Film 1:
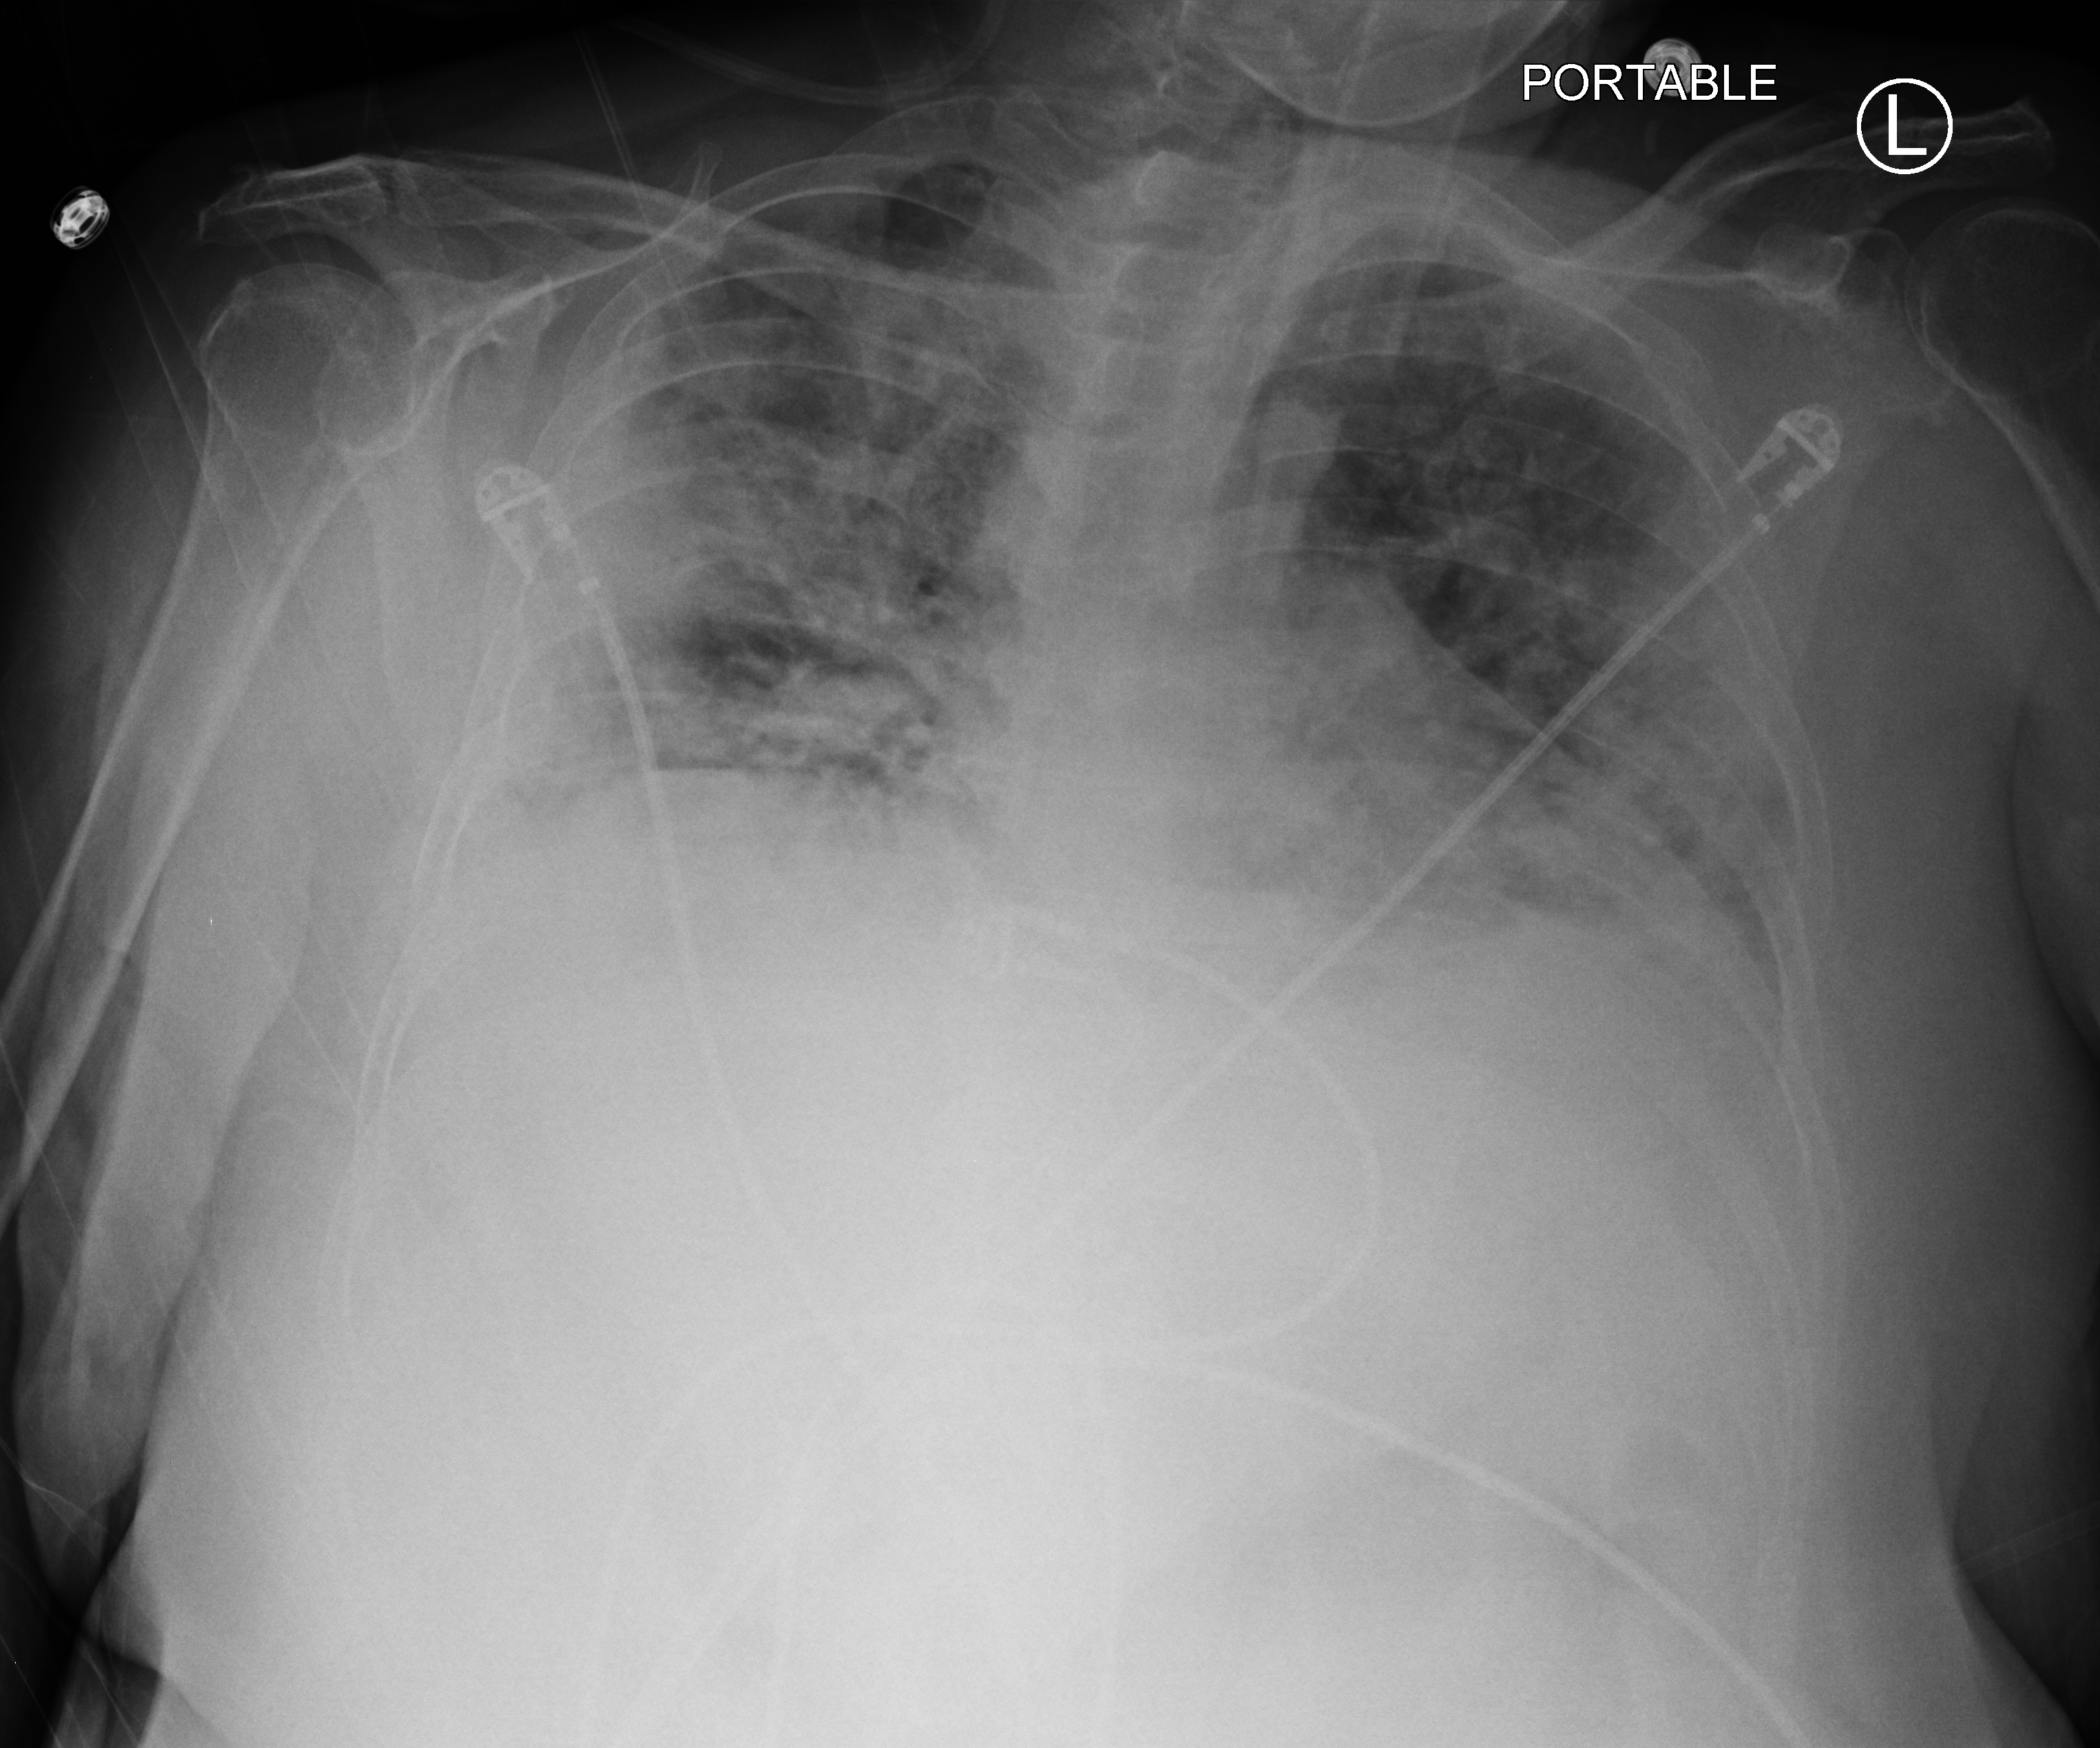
Frontal chest film.
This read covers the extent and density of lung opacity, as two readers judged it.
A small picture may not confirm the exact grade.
Right lung: one reader saw mixed opacity, mostly consolidation, involving over 75%; the other saw mixed opacity, mostly ground-glass, involving 51–75%. Left lung: one reader saw mixed opacity, mostly consolidation, involving 51–75%; the other saw mixed opacity, mostly ground-glass, involving 51–75%.
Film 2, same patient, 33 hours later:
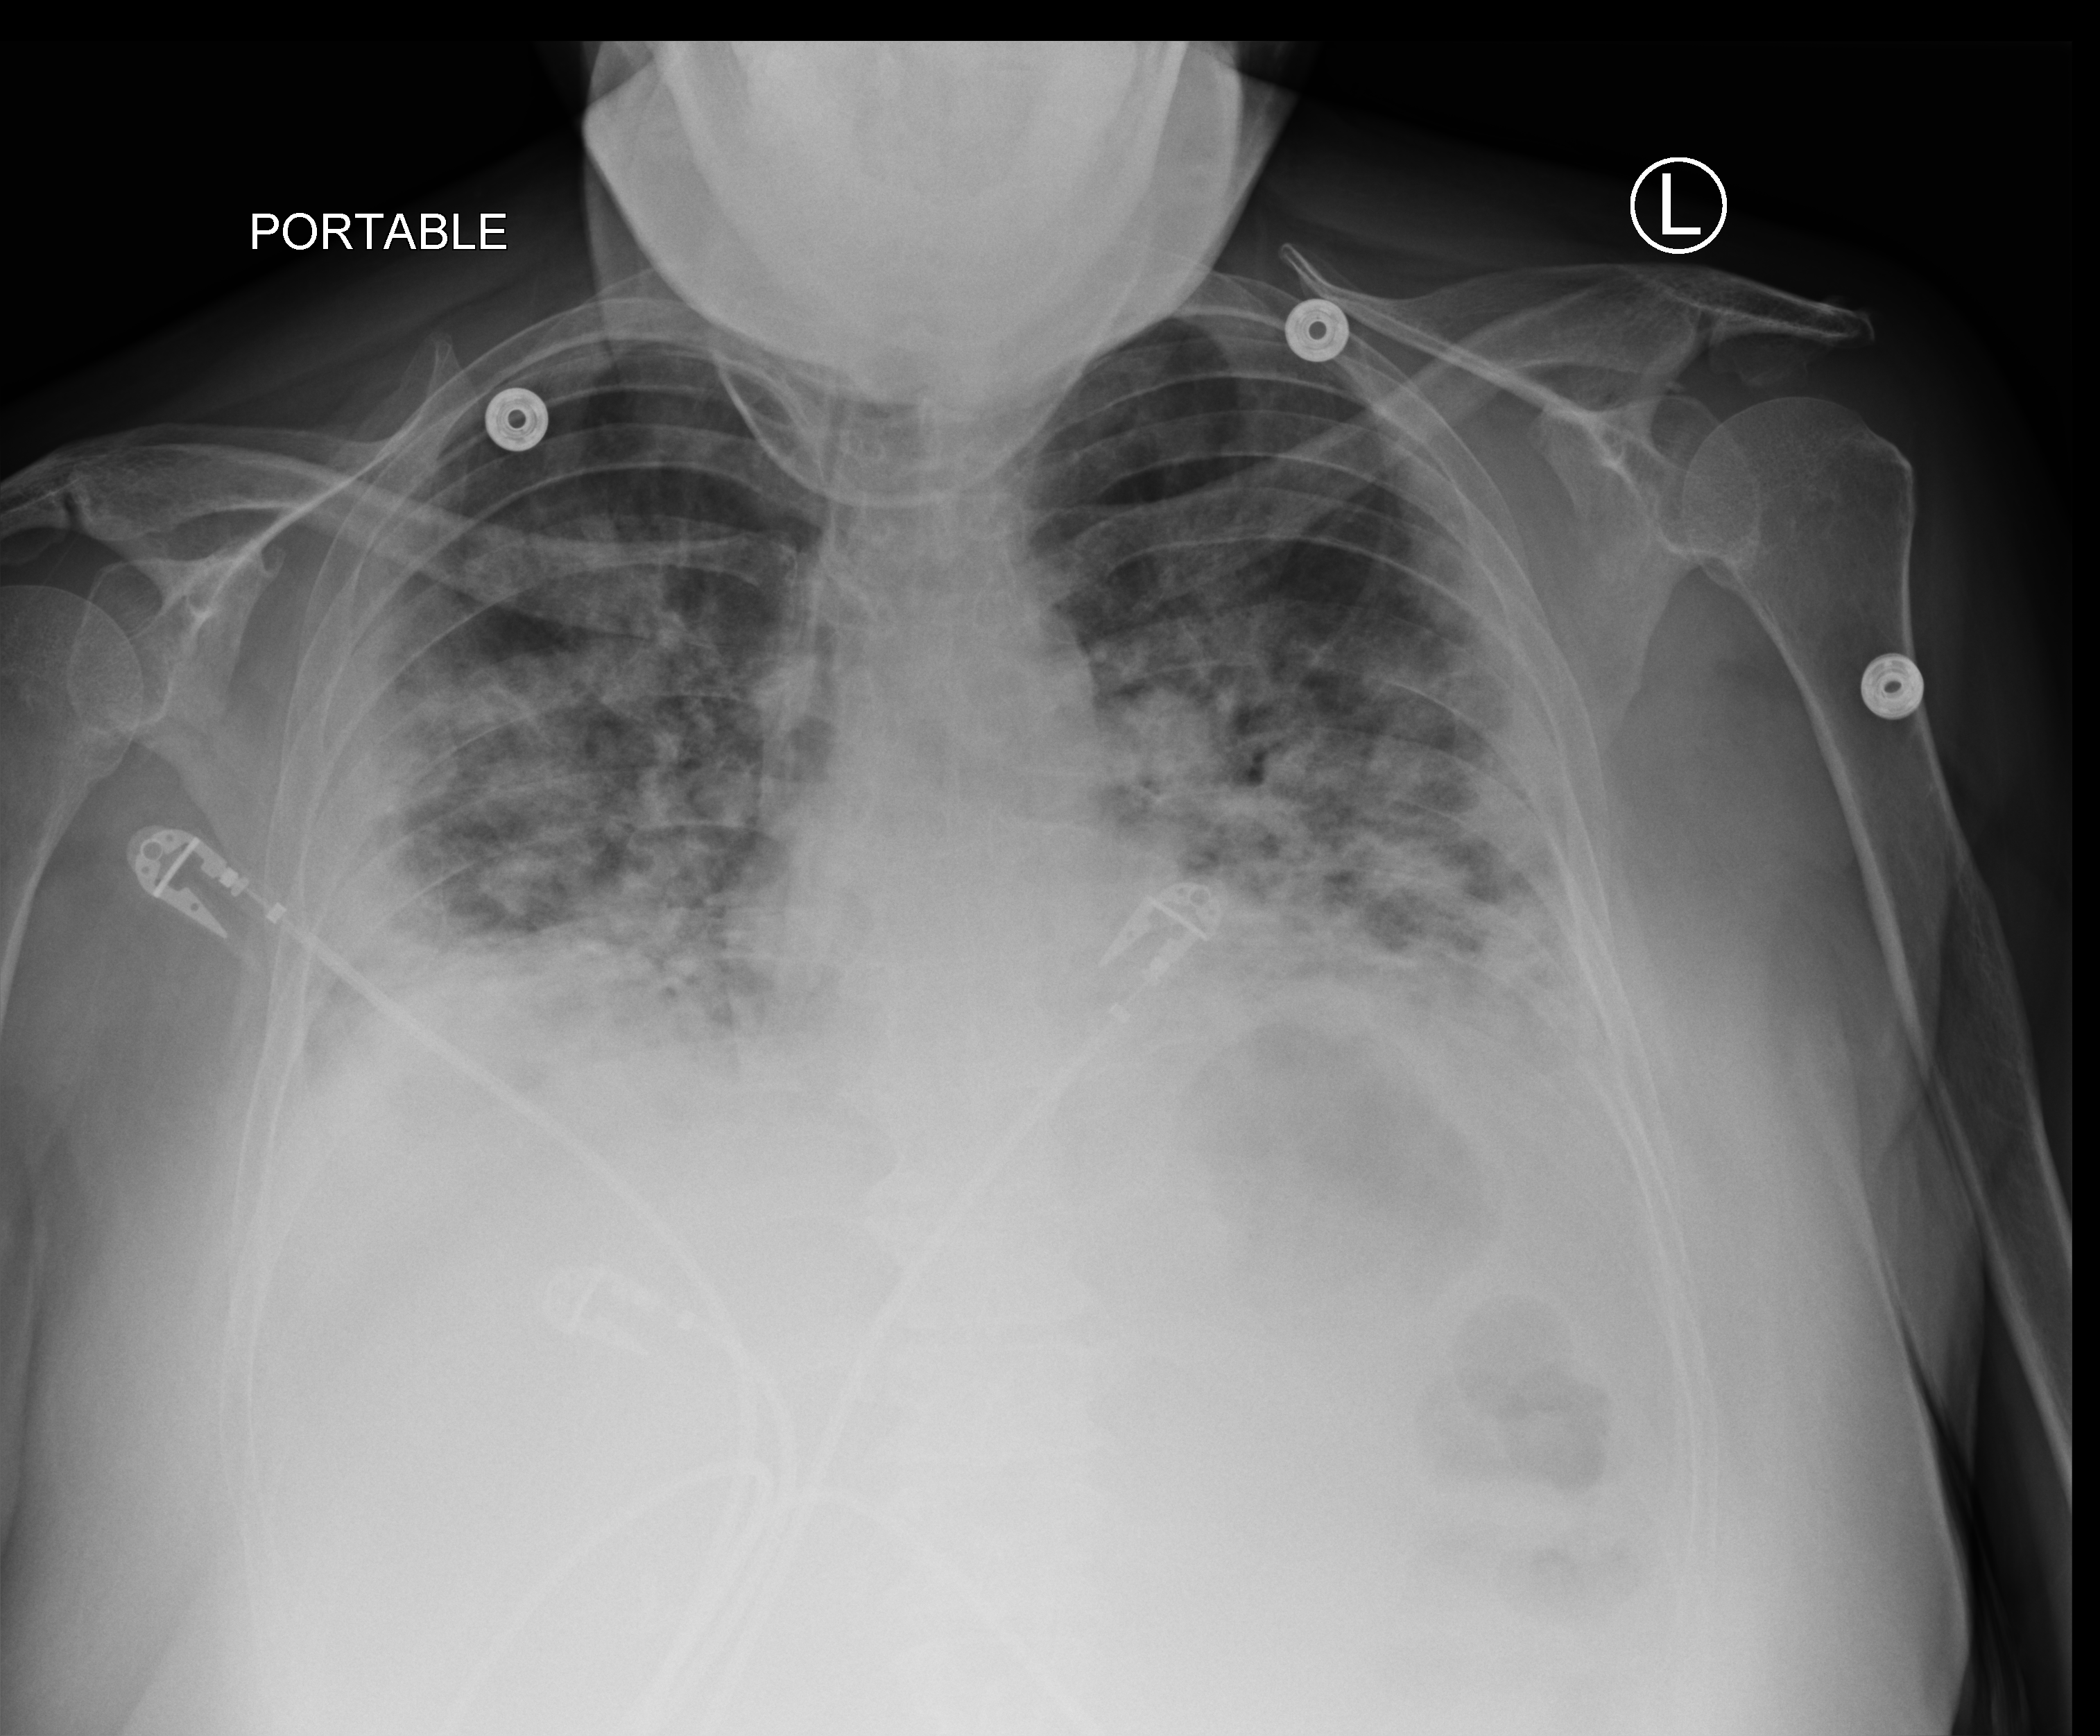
Right lung: one reader saw mixed opacity, mostly consolidation, involving over 75%; the other saw mixed opacity, mostly ground-glass, involving 51–75%. Left lung: one reader saw mixed opacity, mostly consolidation, involving 51–75%; the other saw mixed opacity, mostly ground-glass, involving 51–75%.
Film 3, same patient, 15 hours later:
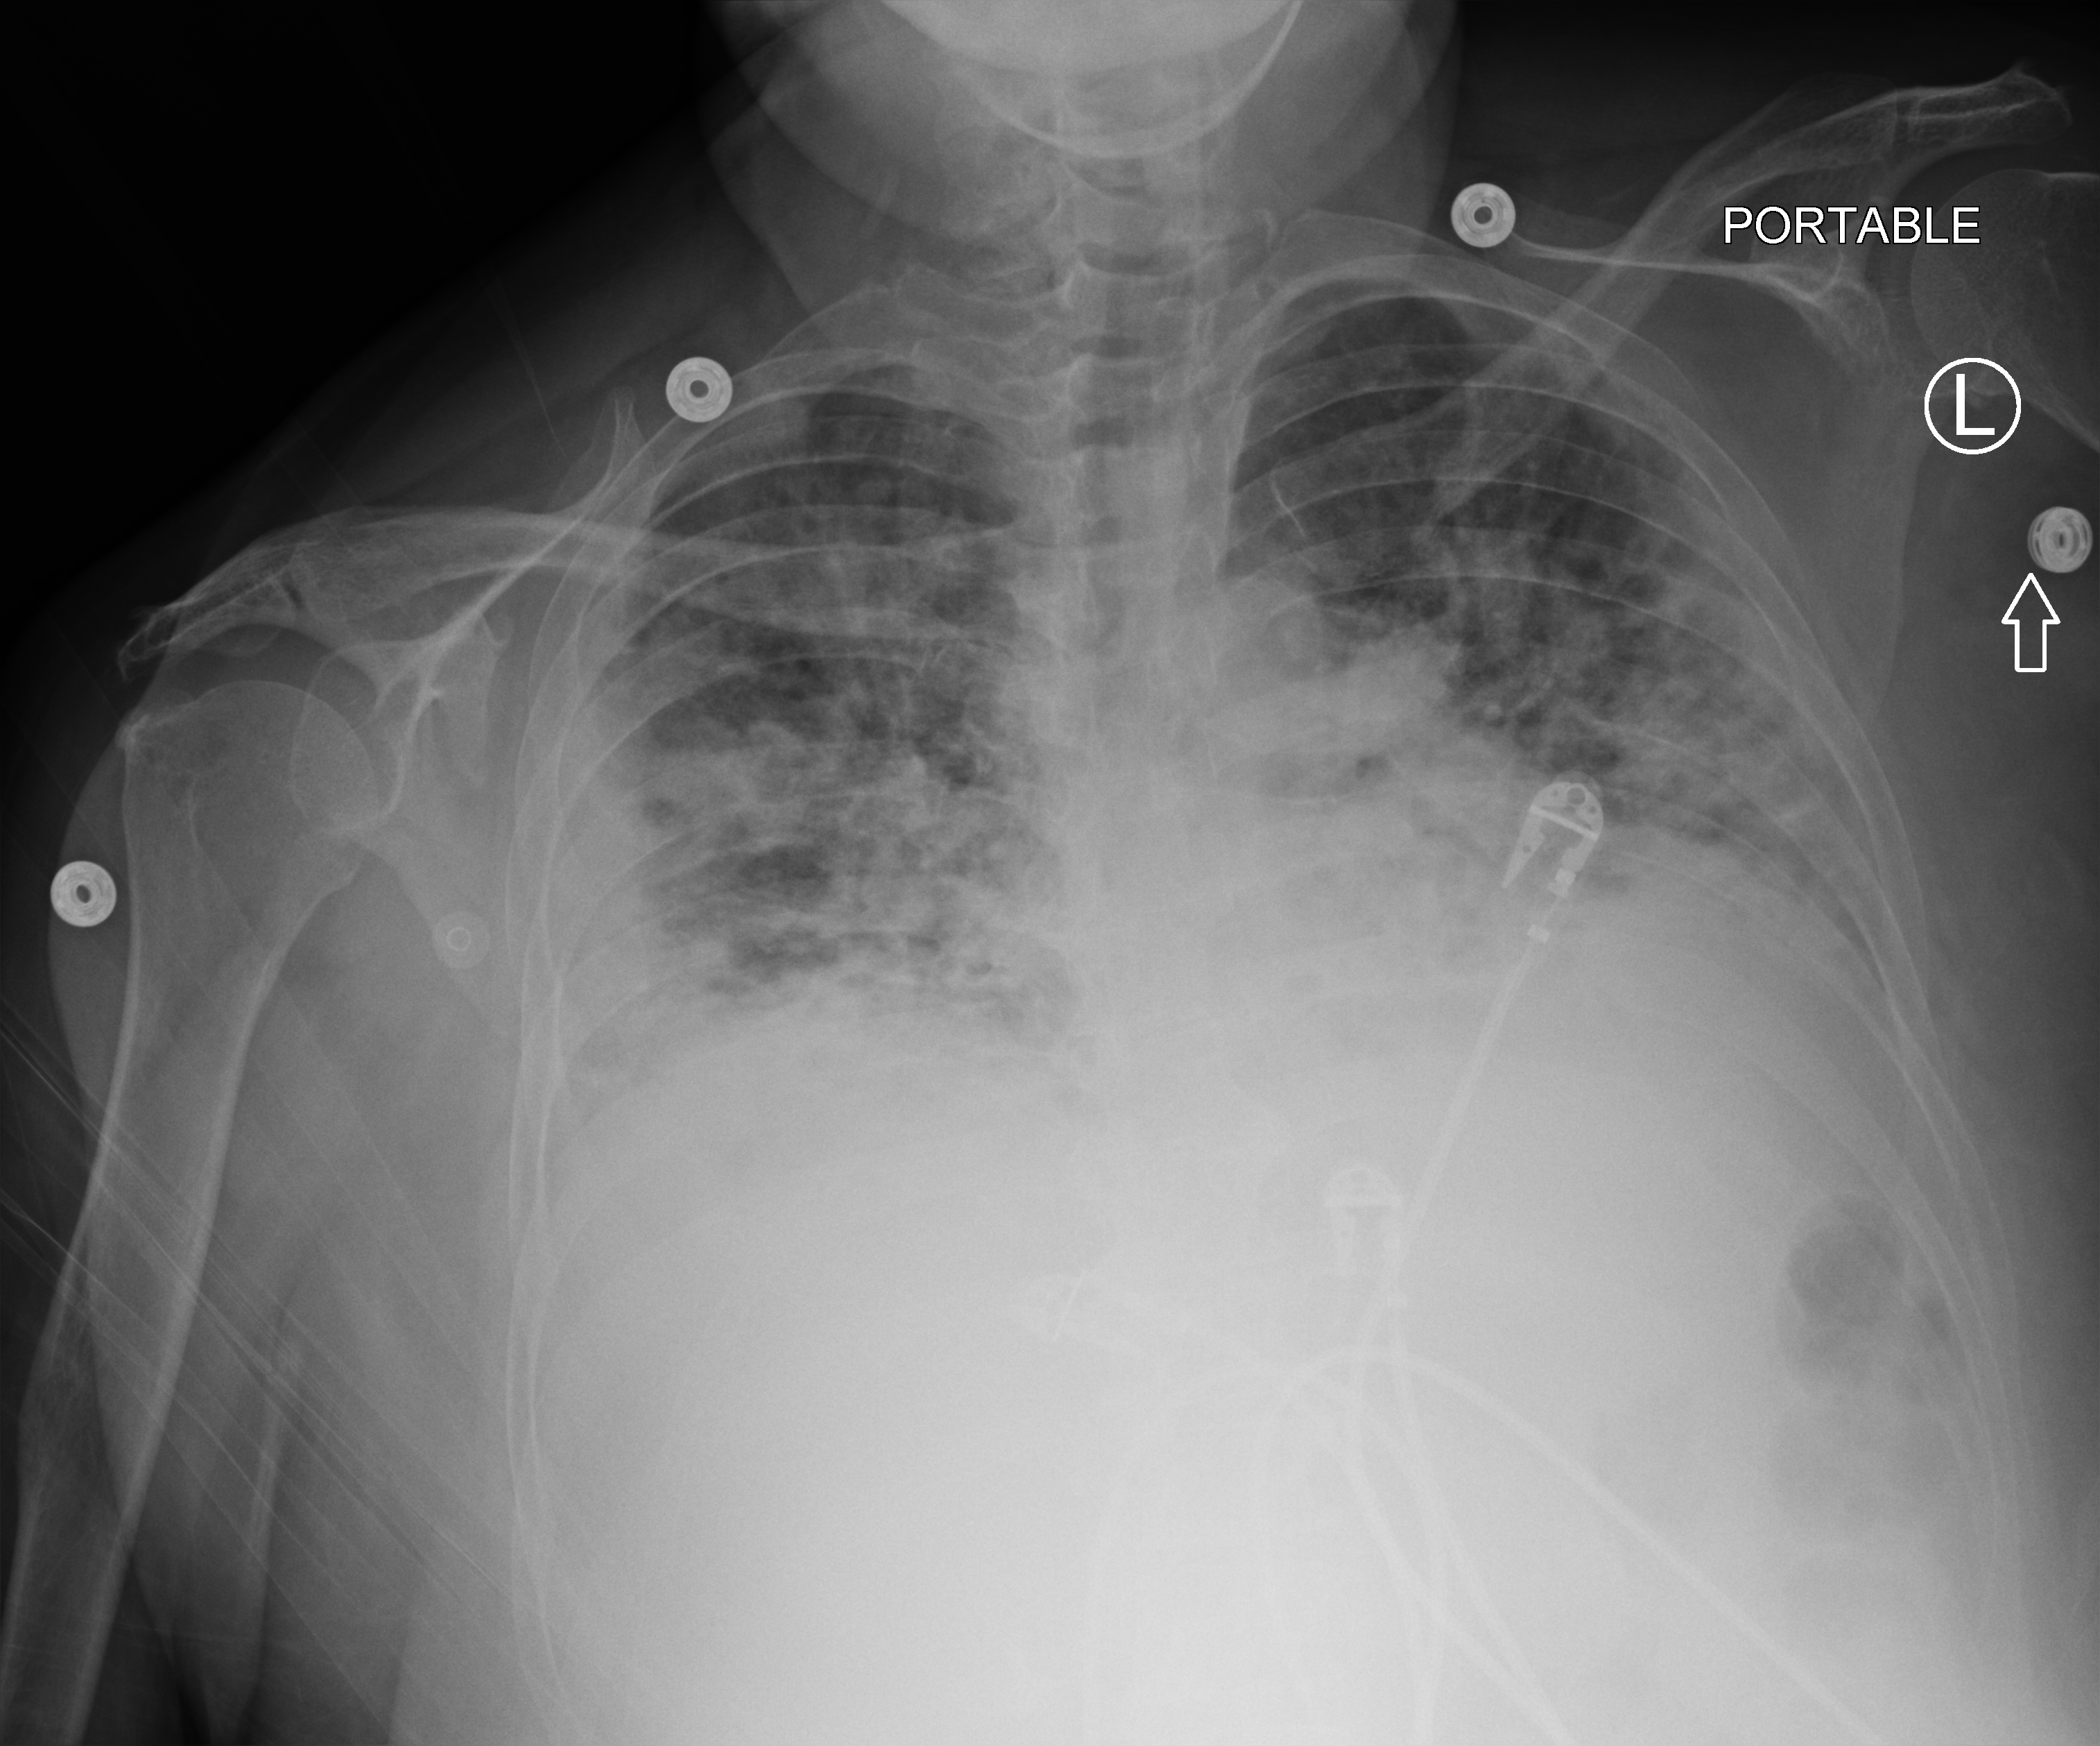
Right lung: one reader saw mixed opacity, mostly consolidation, involving over 75%; the other saw mixed opacity, mostly ground-glass, involving 51–75%. Left lung: one reader saw mixed opacity, mostly consolidation, involving 51–75%; the other saw mixed opacity, mostly ground-glass, involving 51–75%.
Mean total extent is 6.5 of 8 on both the first and the last film.